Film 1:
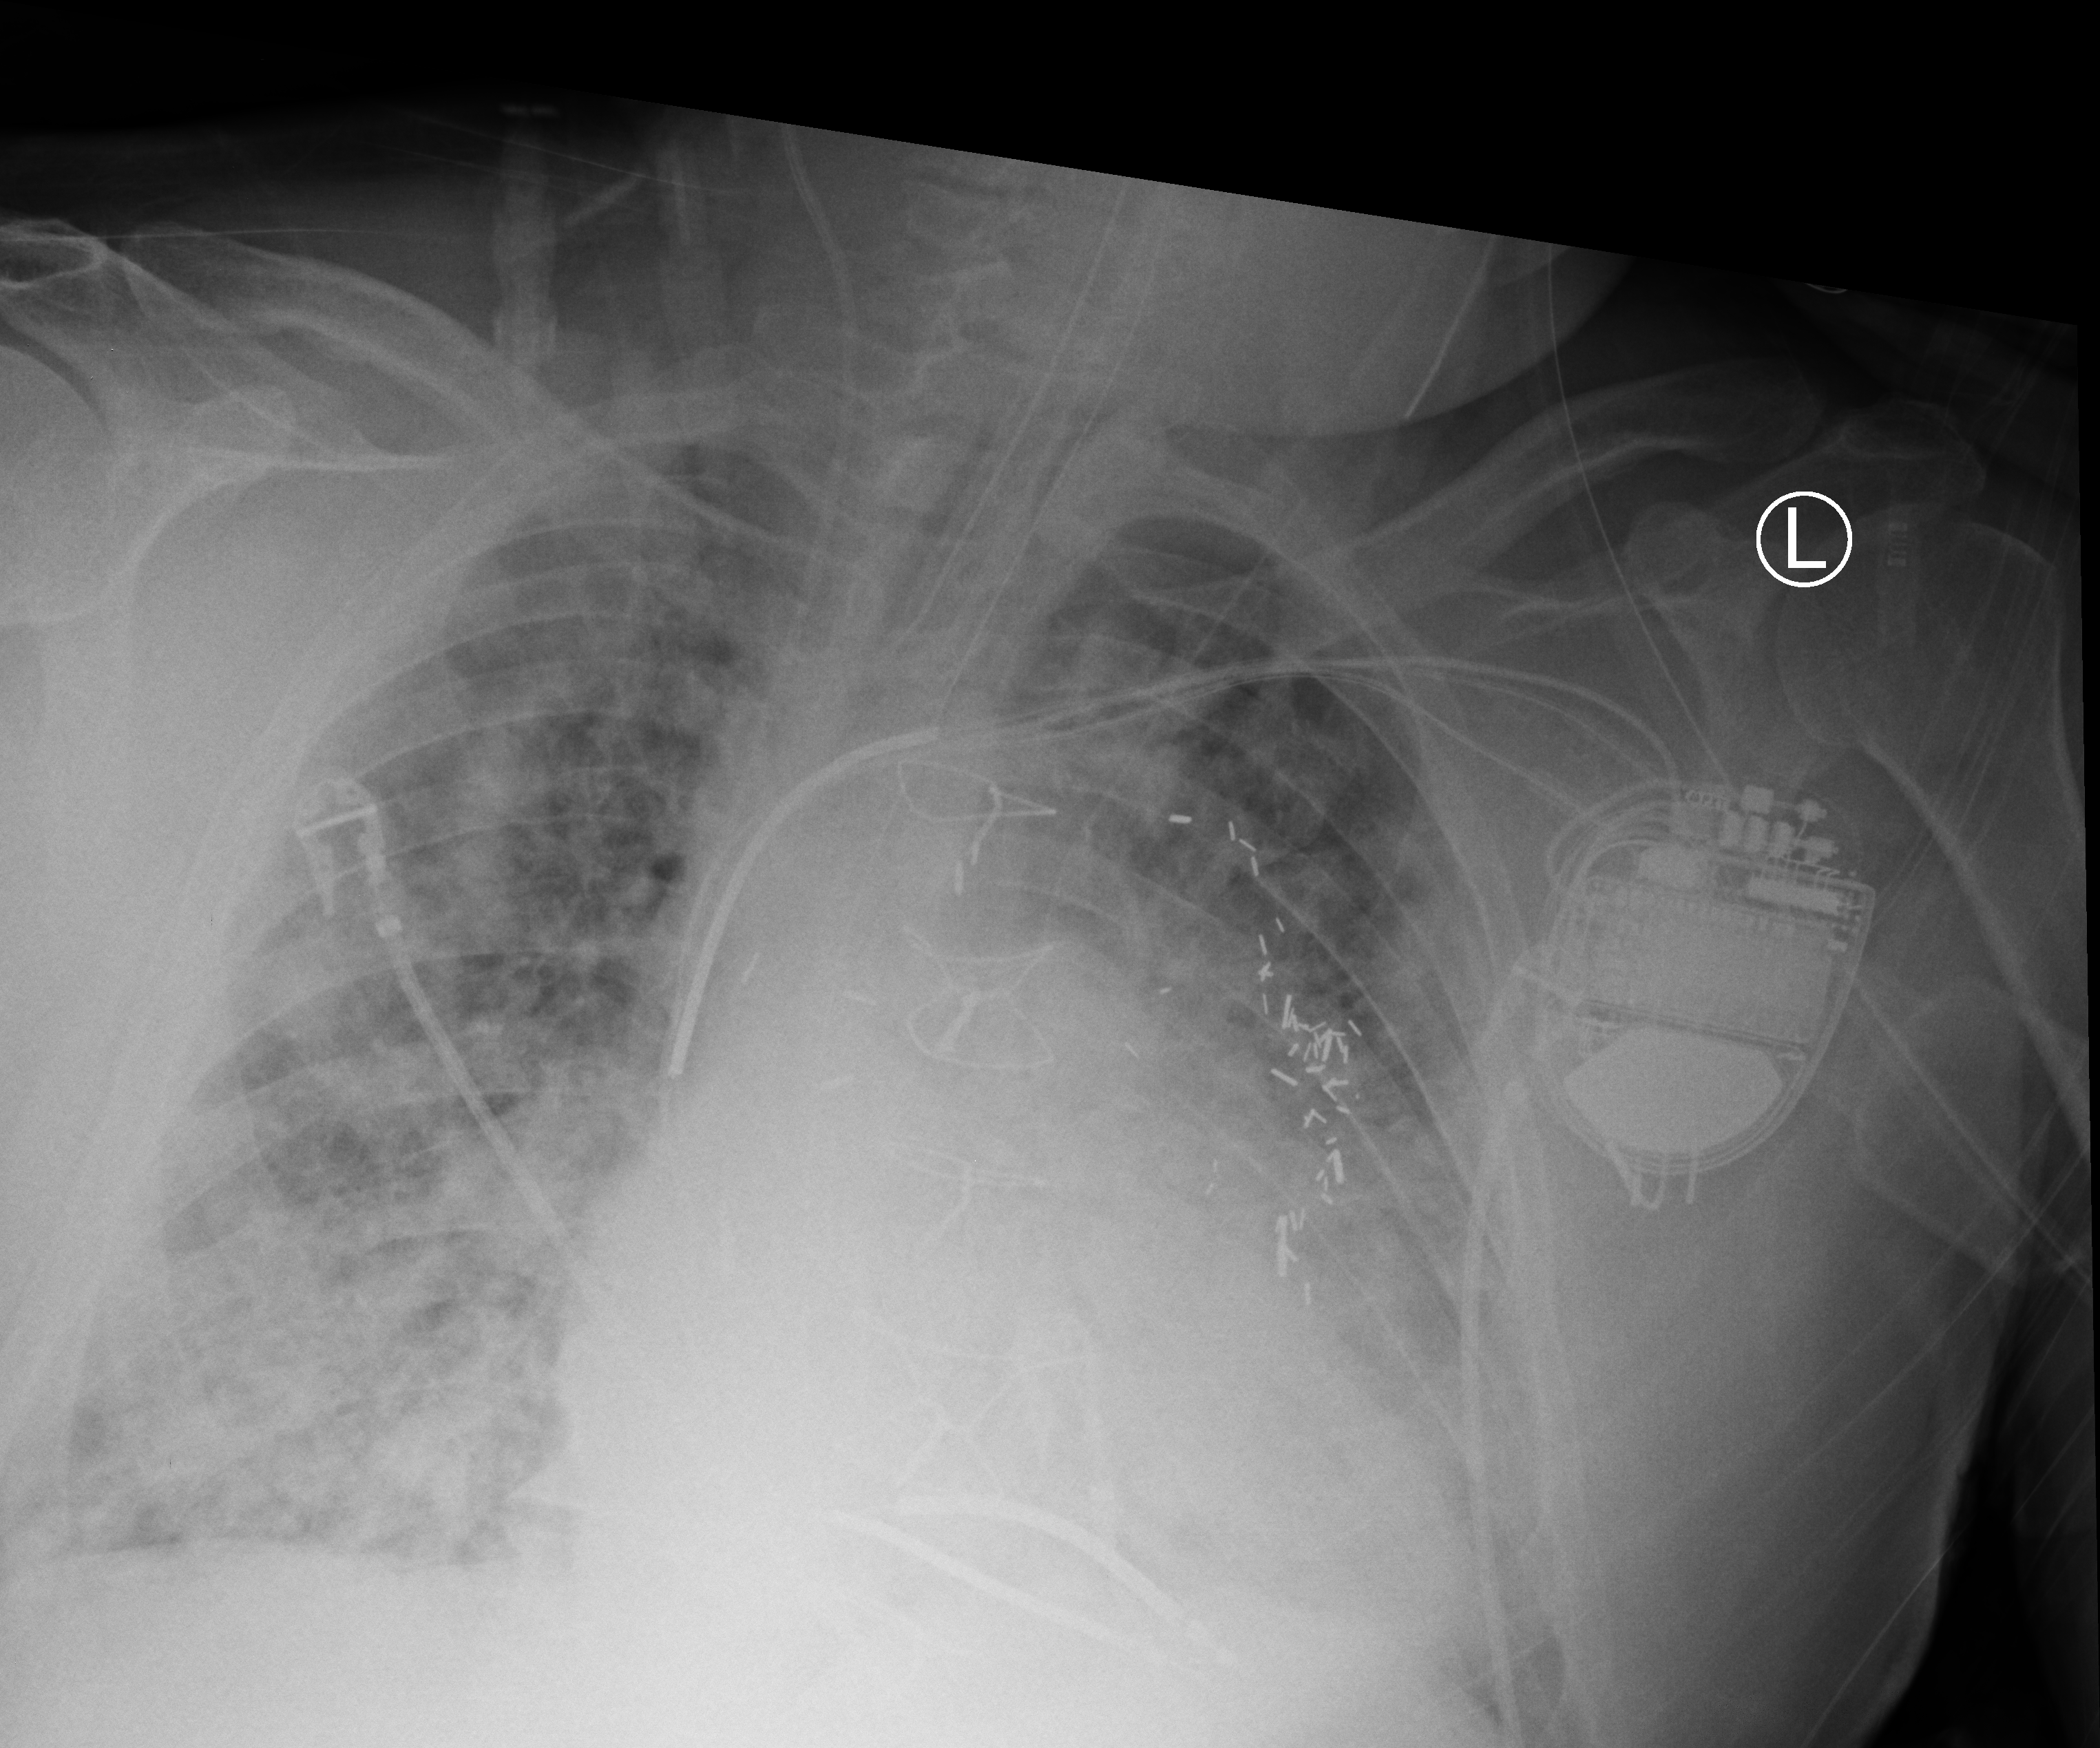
Chest X-ray, frontal view.
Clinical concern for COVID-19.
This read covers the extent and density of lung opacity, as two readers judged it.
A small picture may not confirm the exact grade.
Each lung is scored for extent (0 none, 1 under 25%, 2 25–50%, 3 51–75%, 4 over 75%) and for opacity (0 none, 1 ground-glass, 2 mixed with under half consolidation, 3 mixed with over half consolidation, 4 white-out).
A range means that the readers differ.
Right lung extent 4, opacity 2–3; left lung extent 3–4, opacity 3. Mean totals: extent 7.5 of 8, opacity 5.5 of 8.
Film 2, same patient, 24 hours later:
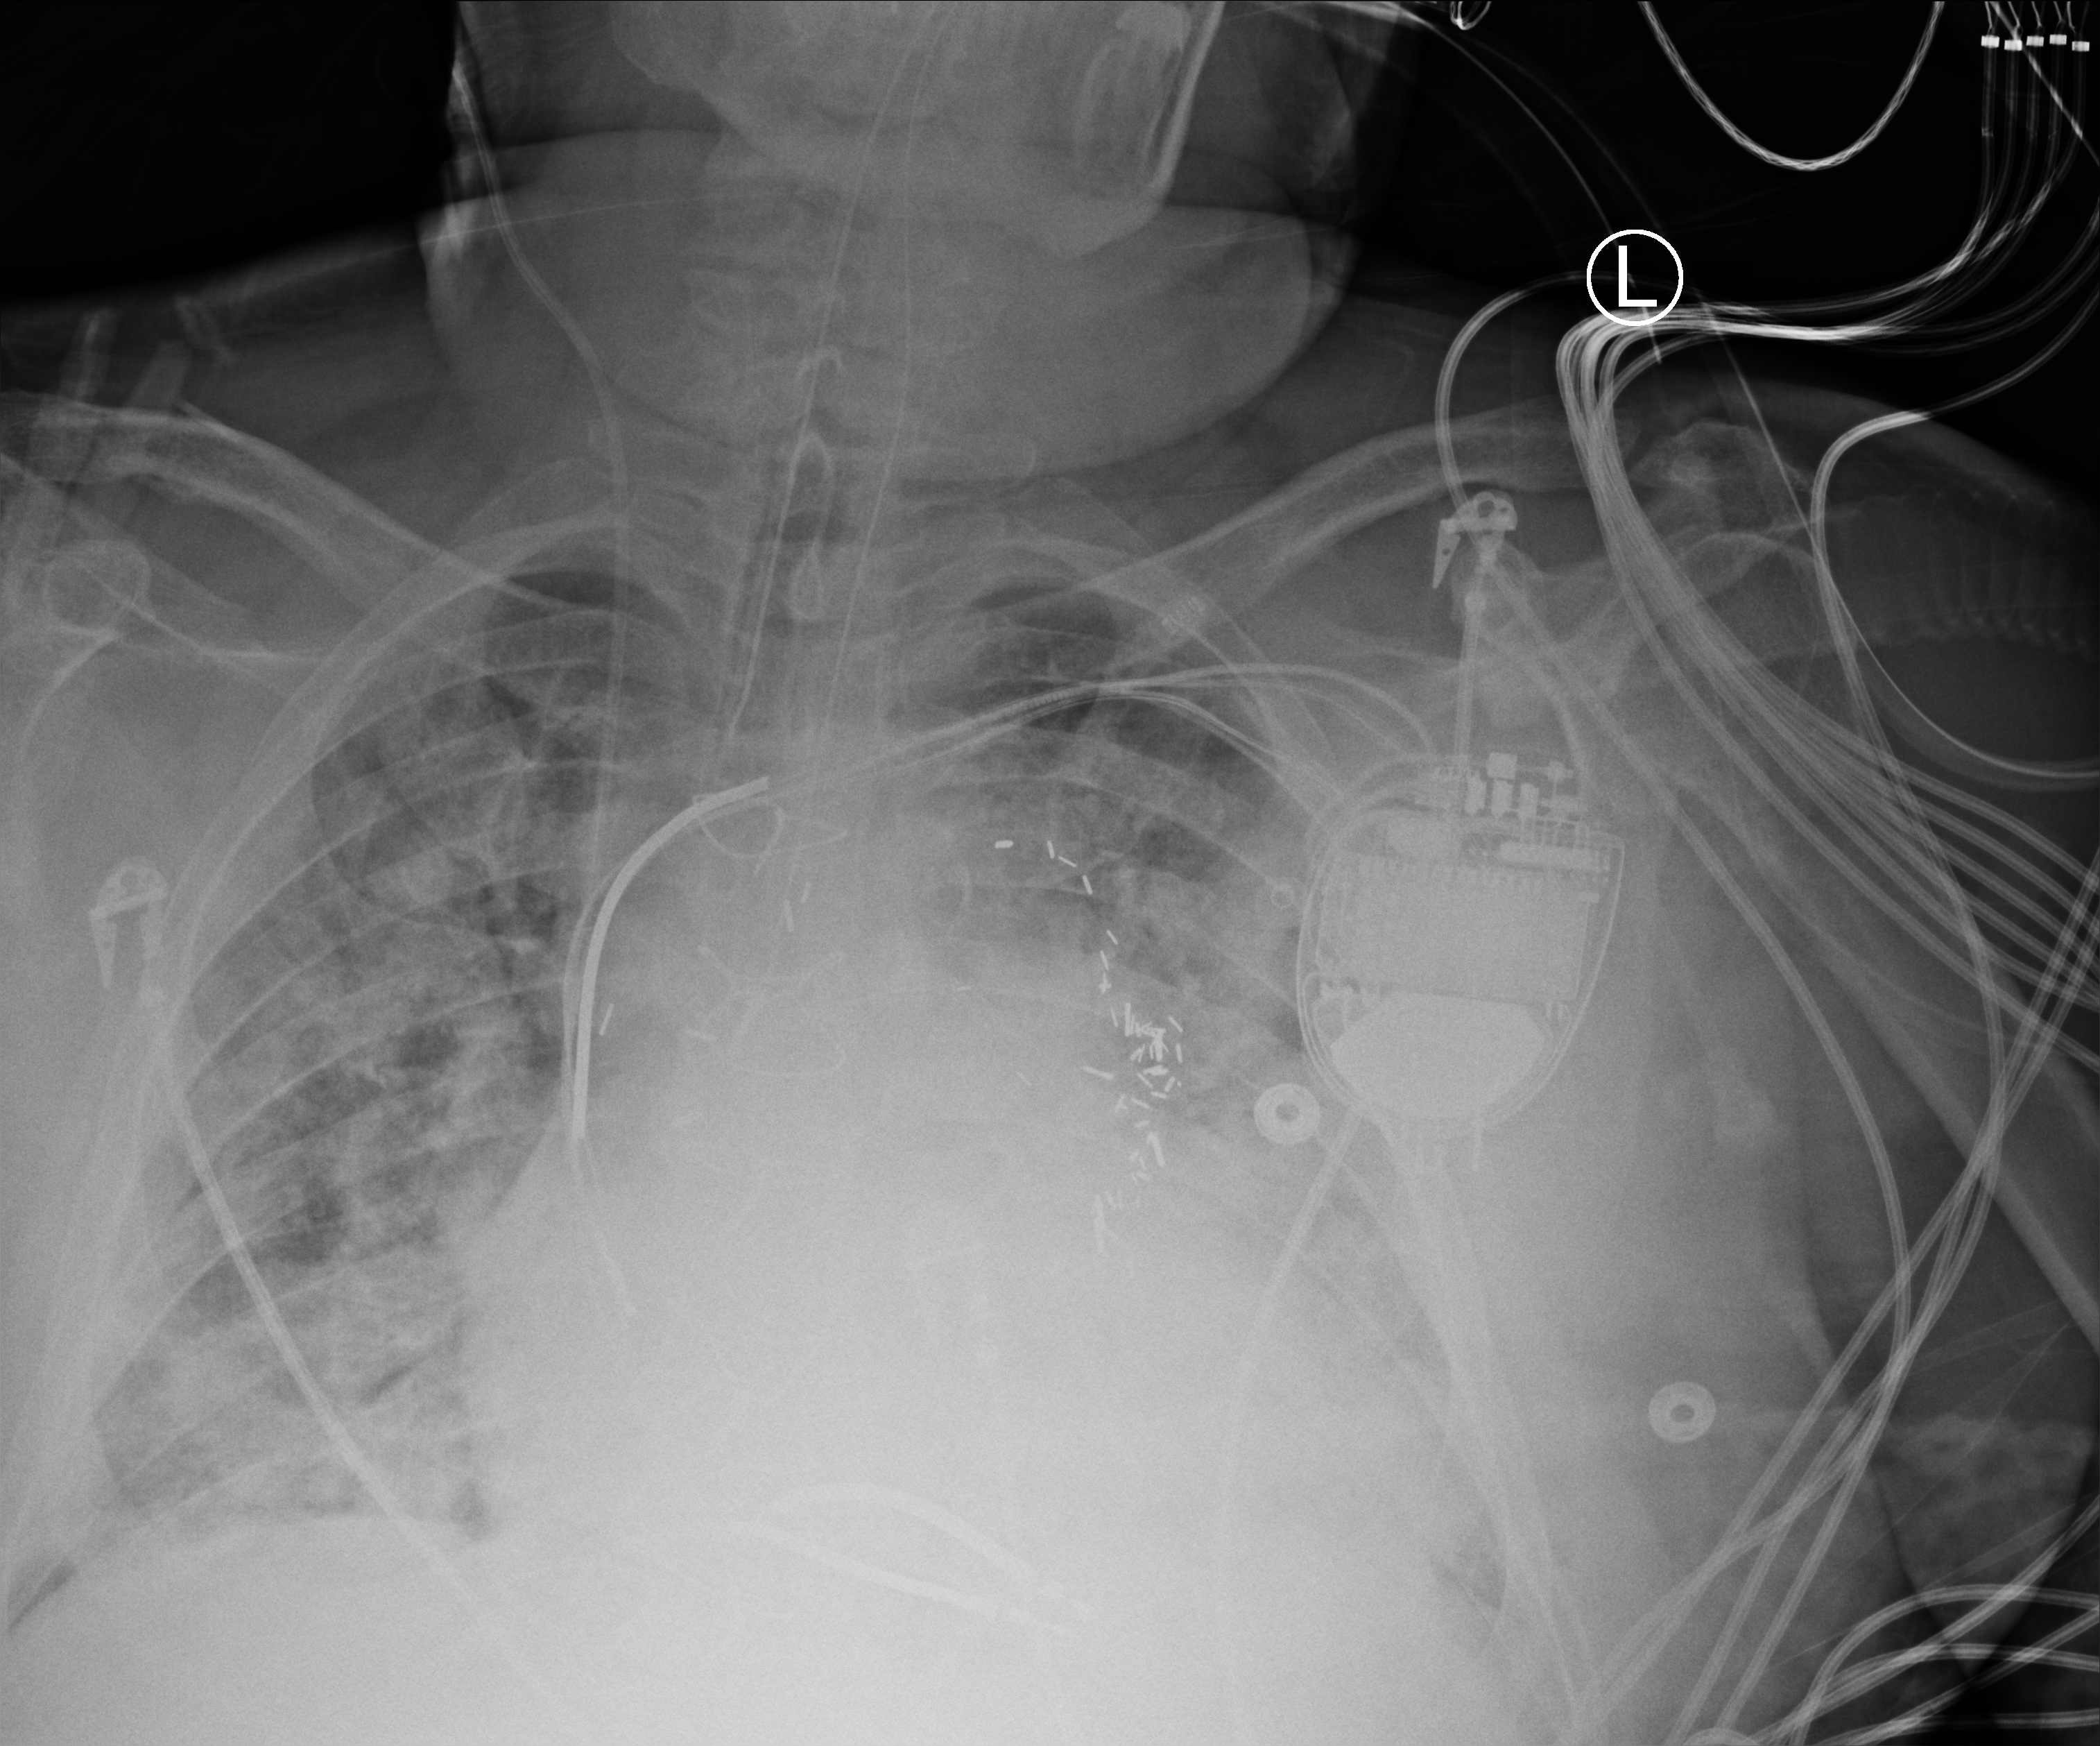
Right lung extent 4, opacity 3; left lung extent 3–4, opacity 3. Mean totals: extent 7.5 of 8, opacity 6 of 8.
The first and last films have the same mean total extent, 7.5 of 8.